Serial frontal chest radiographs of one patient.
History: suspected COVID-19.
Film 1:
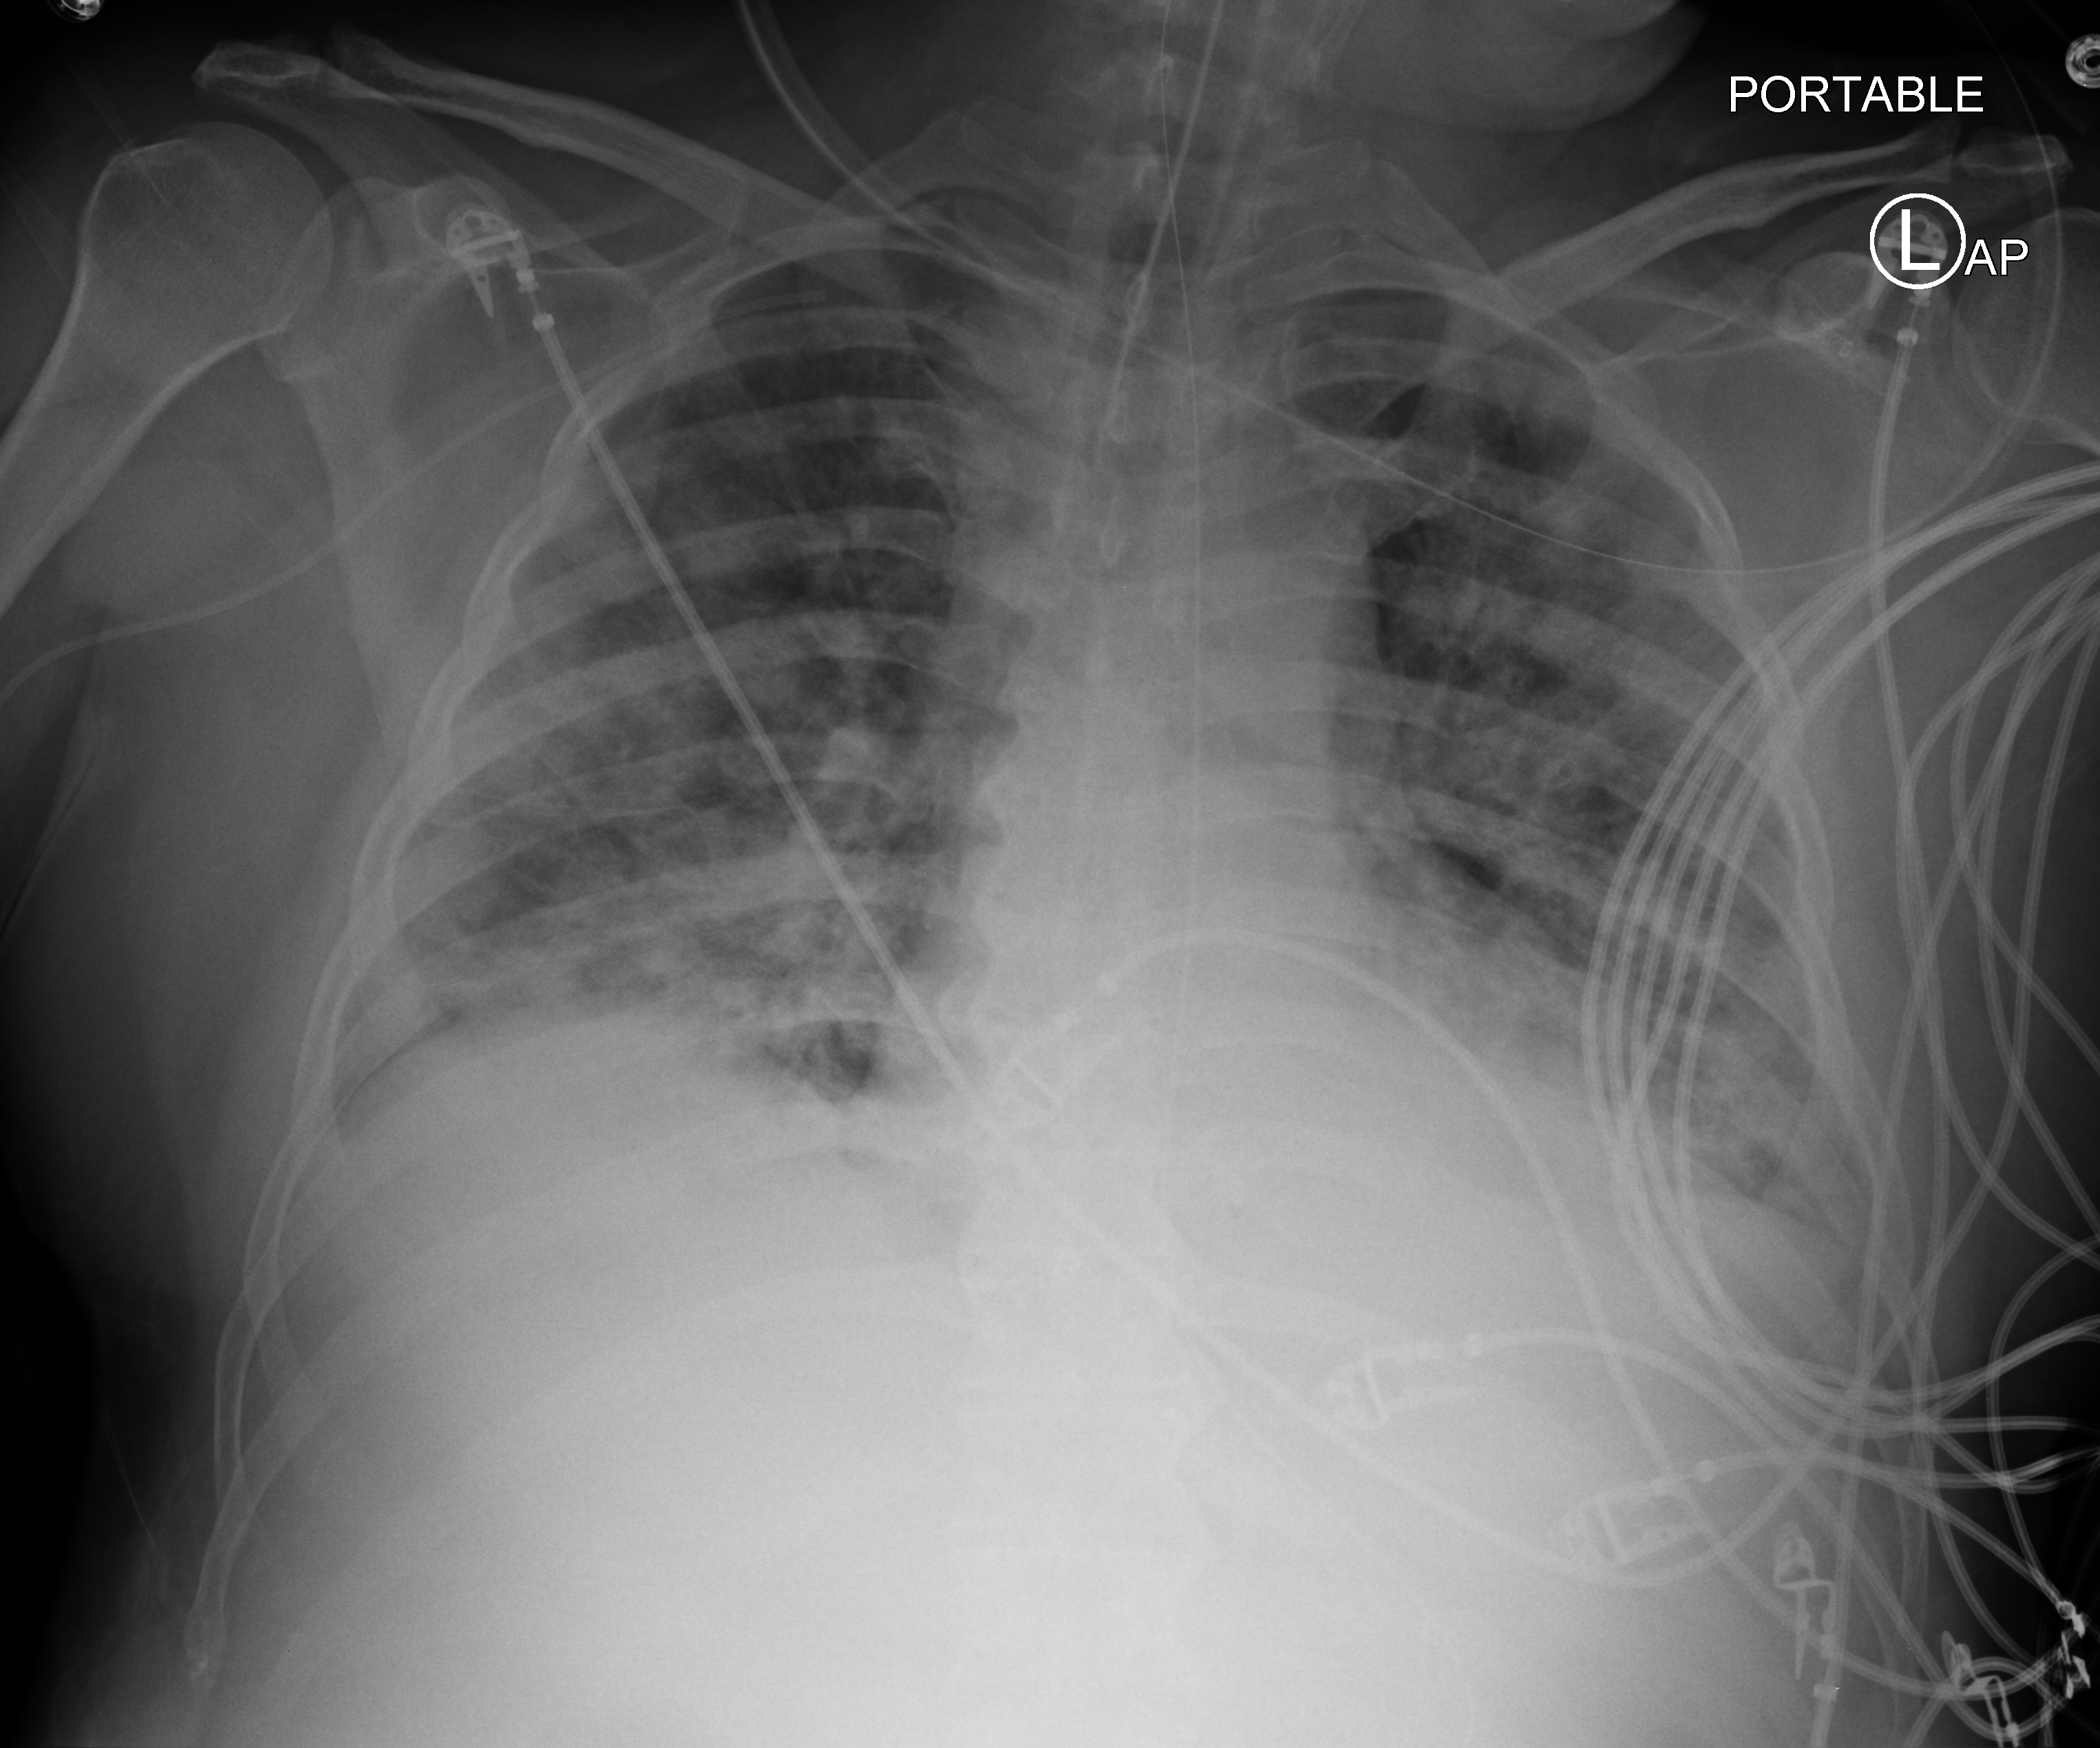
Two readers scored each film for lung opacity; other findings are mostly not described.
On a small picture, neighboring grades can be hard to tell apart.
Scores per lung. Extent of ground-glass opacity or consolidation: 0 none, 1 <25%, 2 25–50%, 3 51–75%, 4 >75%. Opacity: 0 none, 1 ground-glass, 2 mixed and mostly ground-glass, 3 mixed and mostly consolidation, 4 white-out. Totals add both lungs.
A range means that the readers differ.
Right lung extent 4, opacity 3; left lung extent 4, opacity 3. Mean totals: extent 8 of 8, opacity 6 of 8.
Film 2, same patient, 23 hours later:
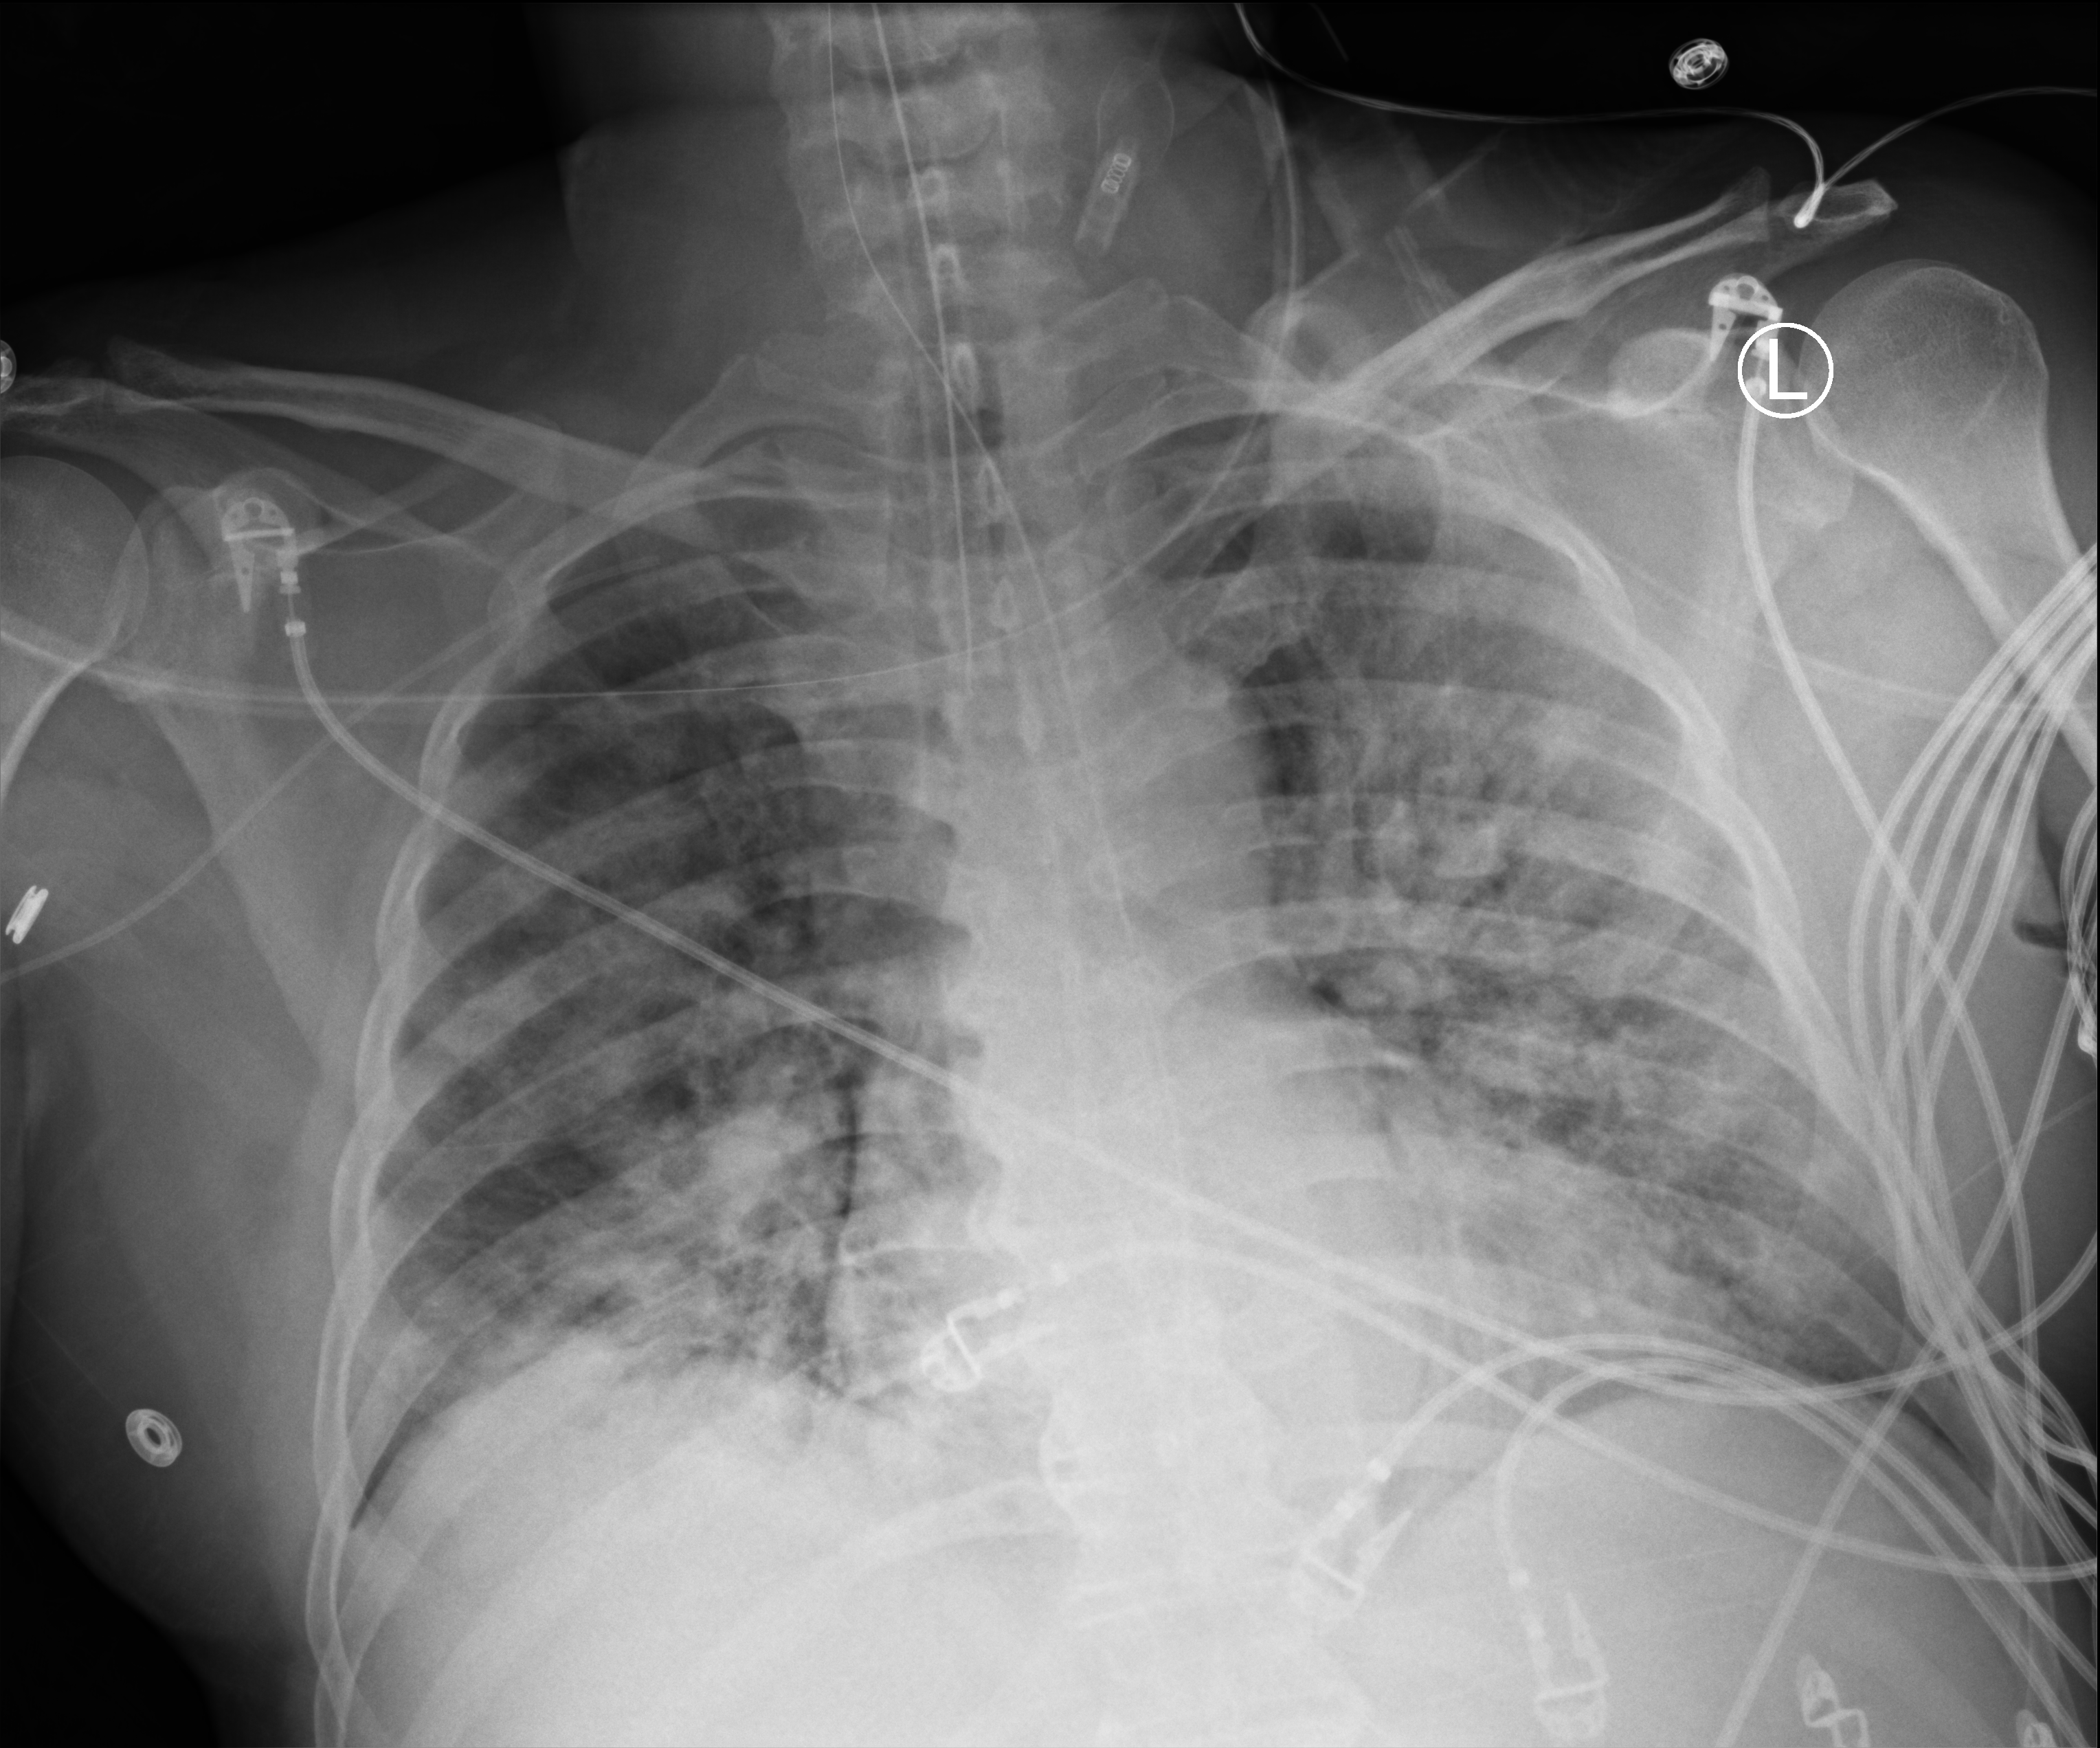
Right lung extent 3–4, opacity 2–3; left lung extent 4, opacity 3. Mean totals: extent 7.5 of 8, opacity 5.5 of 8.
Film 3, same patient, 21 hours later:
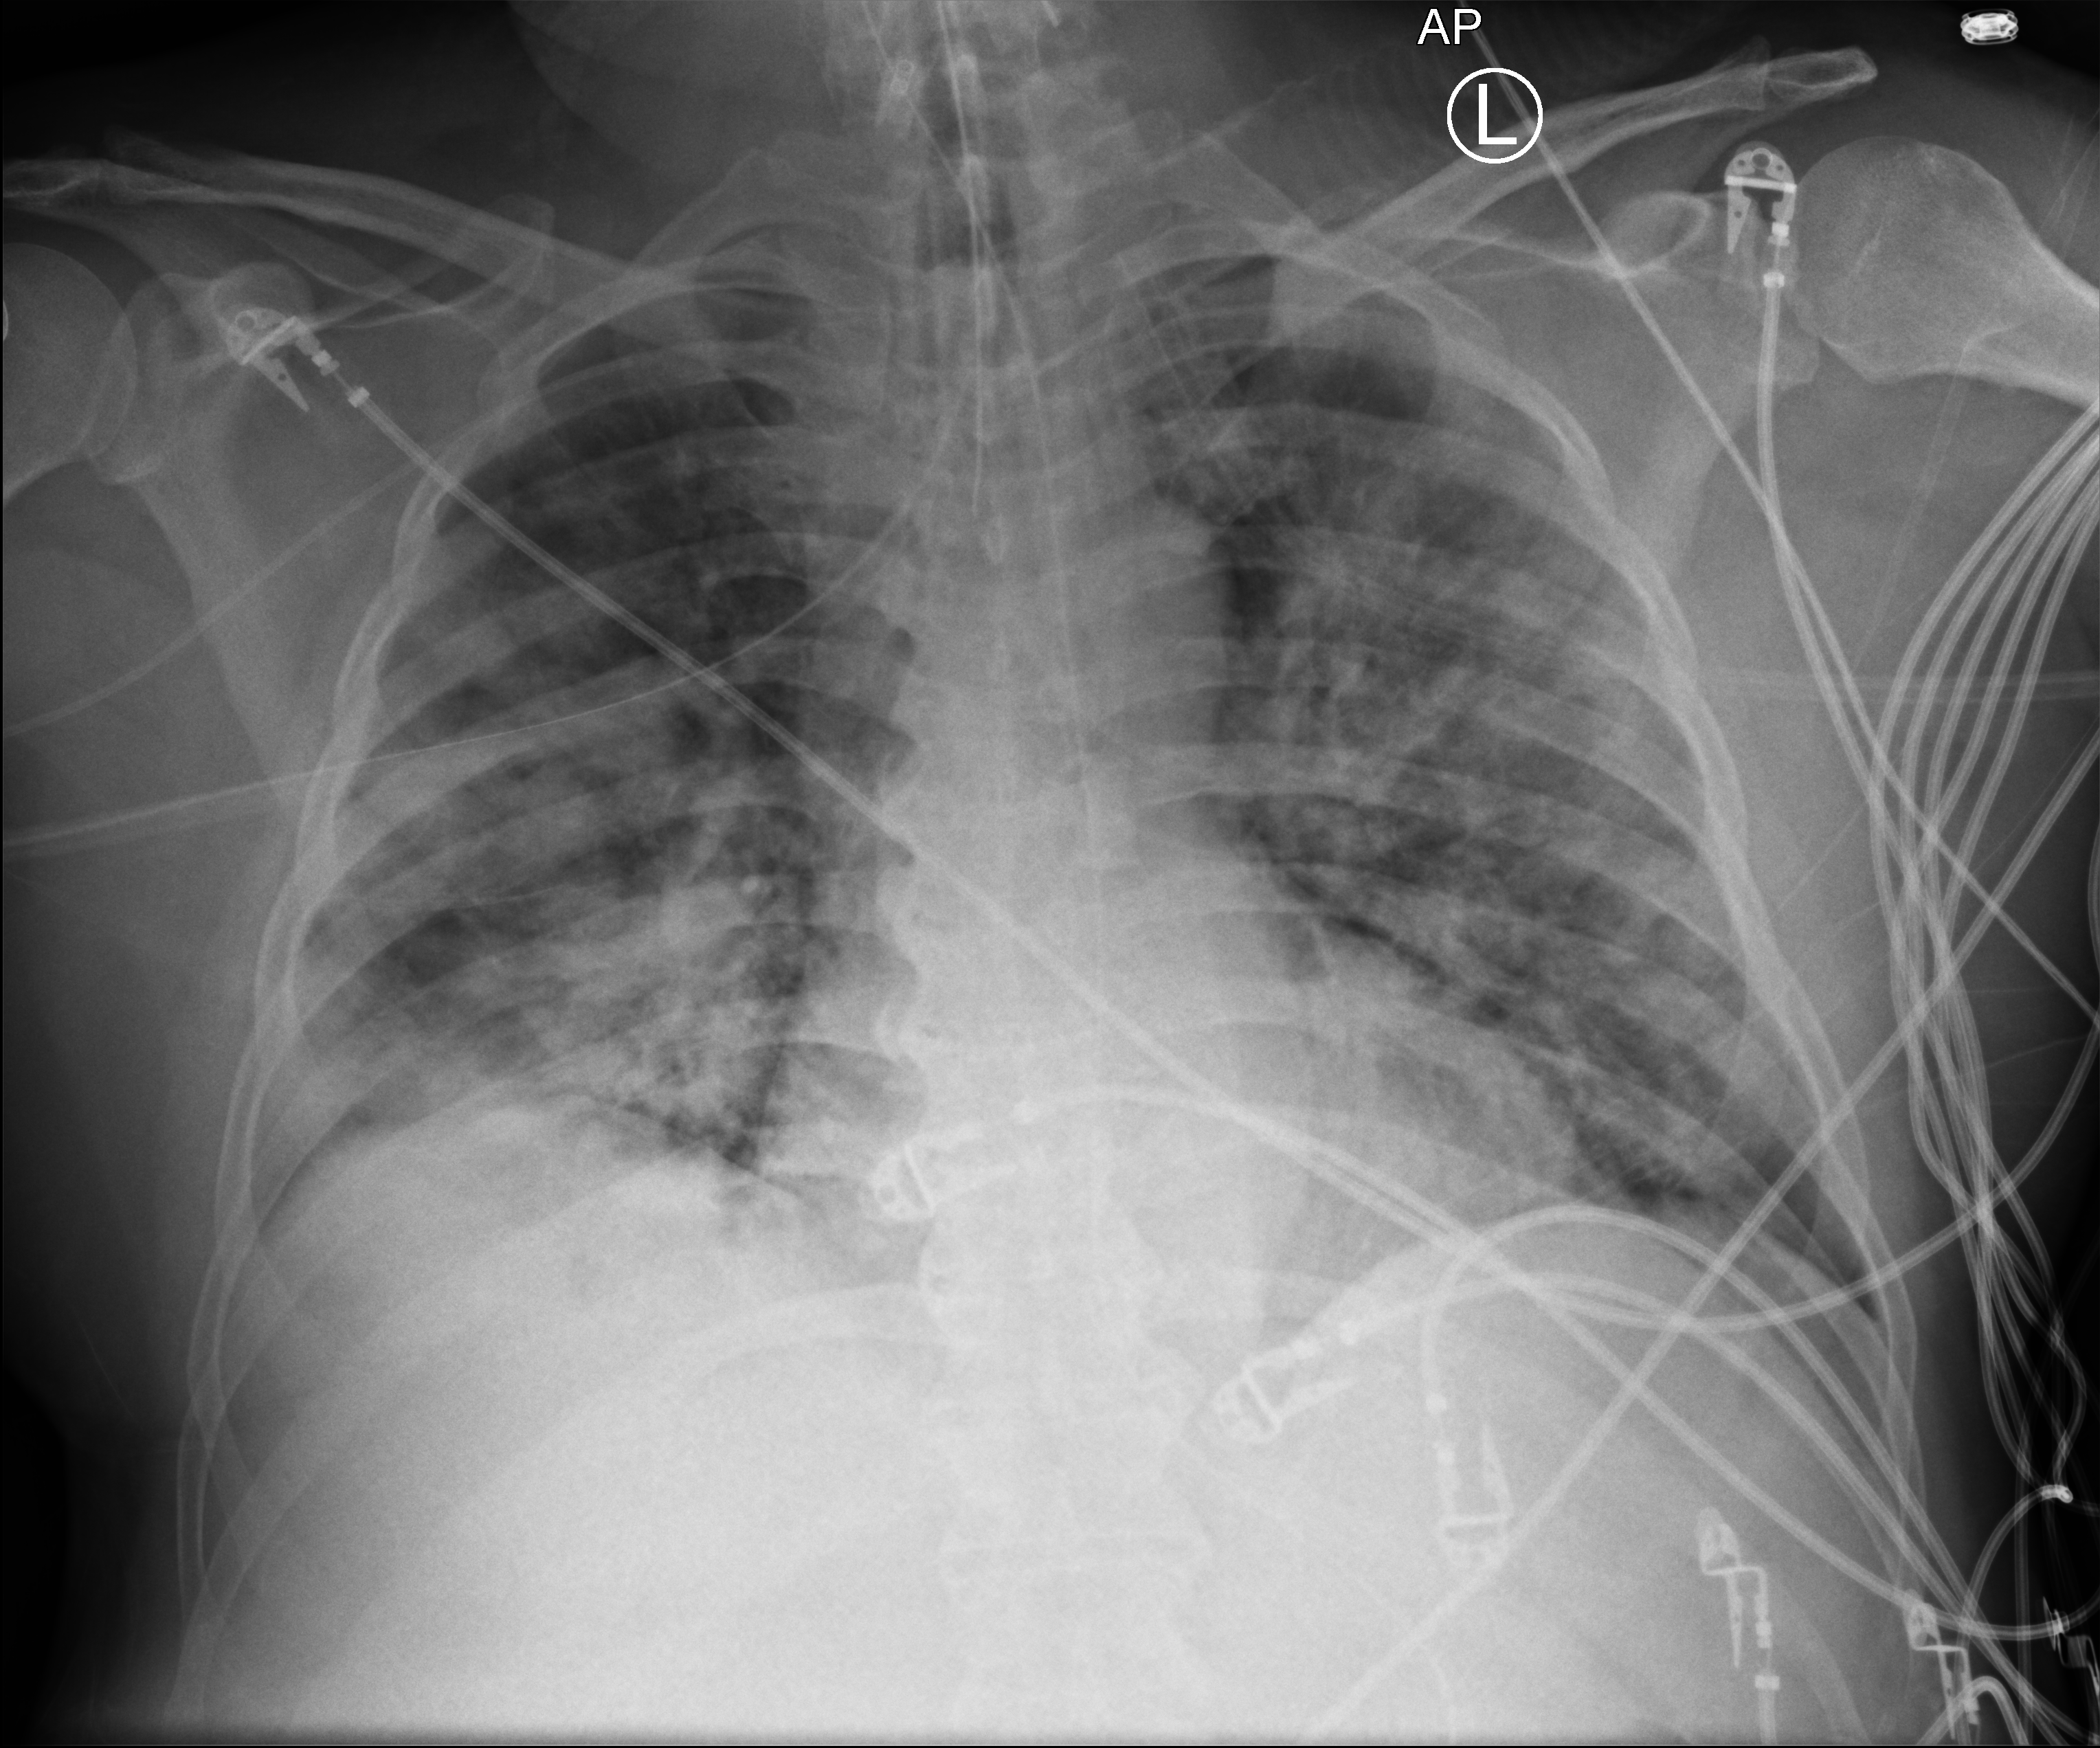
Right lung extent 3–4, opacity 3; left lung extent 4, opacity 3. Mean totals: extent 7.5 of 8, opacity 6 of 8.
Mean total extent fell from 8 of 8 on the first film to 7.5 on the last.